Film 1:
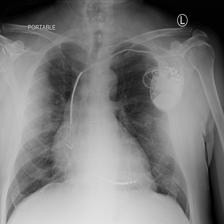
Chest X-ray, frontal view.
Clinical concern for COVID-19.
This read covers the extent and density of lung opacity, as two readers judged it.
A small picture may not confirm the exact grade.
Right lung: mixed opacity, mostly ground-glass, involving 25–50%. Left lung: one reader saw ground-glass opacity, involving under 25%; the other saw mixed opacity, mostly ground-glass, involving 25–50%.
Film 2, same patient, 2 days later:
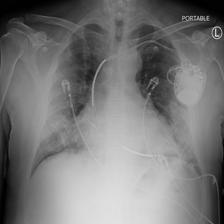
Right lung: mixed opacity, mostly ground-glass, involving 51–75%. Left lung: mixed opacity, mostly ground-glass, involving 25–50%.
Mean total extent rose from 3.5 of 8 on the first film to 5 on the last.